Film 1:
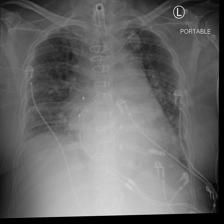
Frontal chest film.
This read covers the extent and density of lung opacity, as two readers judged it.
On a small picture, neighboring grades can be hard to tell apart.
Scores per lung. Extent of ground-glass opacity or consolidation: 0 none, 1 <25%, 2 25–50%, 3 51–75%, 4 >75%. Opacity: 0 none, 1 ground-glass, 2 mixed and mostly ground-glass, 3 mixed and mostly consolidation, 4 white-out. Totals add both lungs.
Reader 1: extent right 3, left 2 (total 5); opacity right 1, left 1 (total 2).
Reader 2: extent right 4, left 3 (total 7); opacity right 2, left 2 (total 4).
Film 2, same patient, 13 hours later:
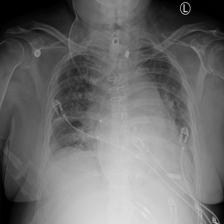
Reader 1: extent right 3, left 2 (total 5); opacity right 1, left 1 (total 2).
Reader 2: extent right 3, left 3 (total 6); opacity right 2, left 2 (total 4).
From the first film to the last, mean total extent fell from 6 to 5.5 of 8.